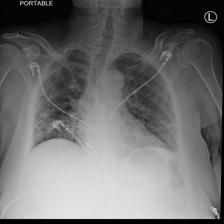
Frontal chest film.
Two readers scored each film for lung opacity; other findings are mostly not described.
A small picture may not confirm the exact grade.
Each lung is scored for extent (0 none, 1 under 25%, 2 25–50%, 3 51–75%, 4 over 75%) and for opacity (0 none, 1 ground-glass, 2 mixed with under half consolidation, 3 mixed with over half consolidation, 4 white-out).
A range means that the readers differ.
Right lung extent 3, opacity 2; left lung extent 2–3, opacity 2. Mean totals: extent 5.5 of 8, opacity 4 of 8.